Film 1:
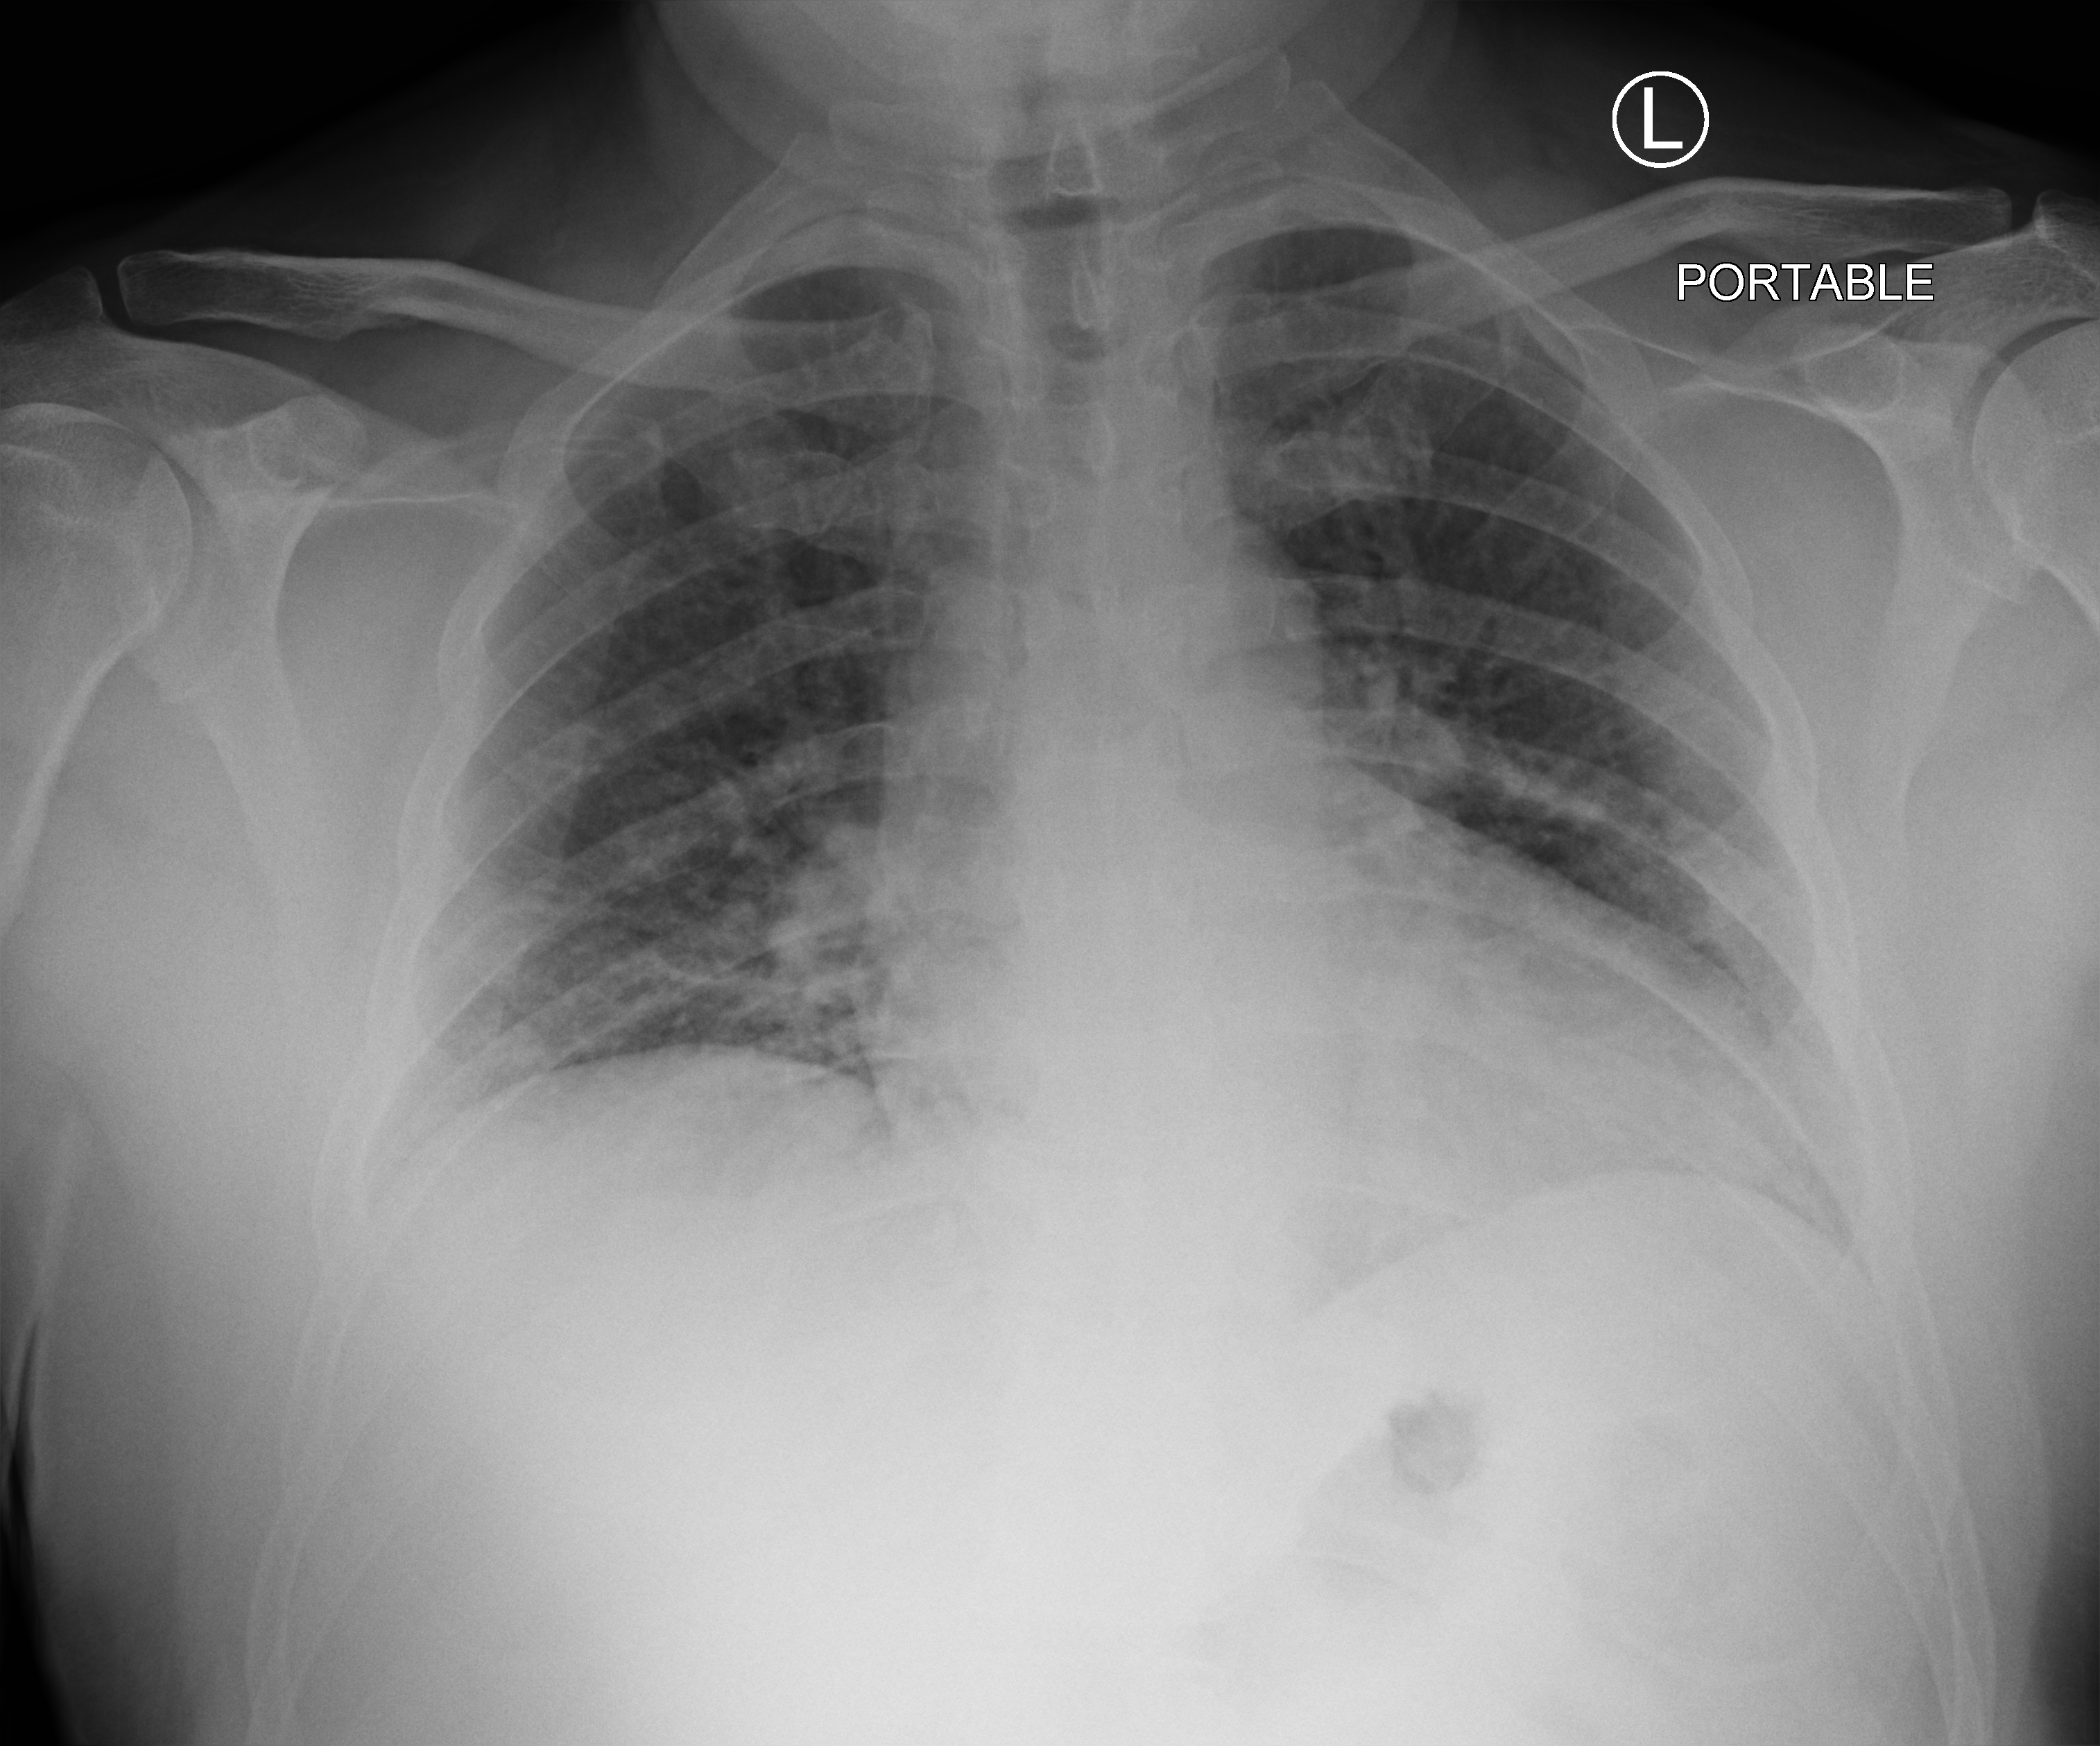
Frontal chest film.
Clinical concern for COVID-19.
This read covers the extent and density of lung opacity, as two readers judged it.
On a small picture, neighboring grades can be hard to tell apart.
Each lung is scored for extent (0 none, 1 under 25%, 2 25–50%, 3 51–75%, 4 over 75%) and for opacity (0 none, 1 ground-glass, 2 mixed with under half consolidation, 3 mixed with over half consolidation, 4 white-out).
Reader 1: extent right 1, left 1 (total 2); opacity right 1, left 1 (total 2).
Reader 2: extent right 0, left 0 (total 0); opacity right 0, left 0 (total 0).
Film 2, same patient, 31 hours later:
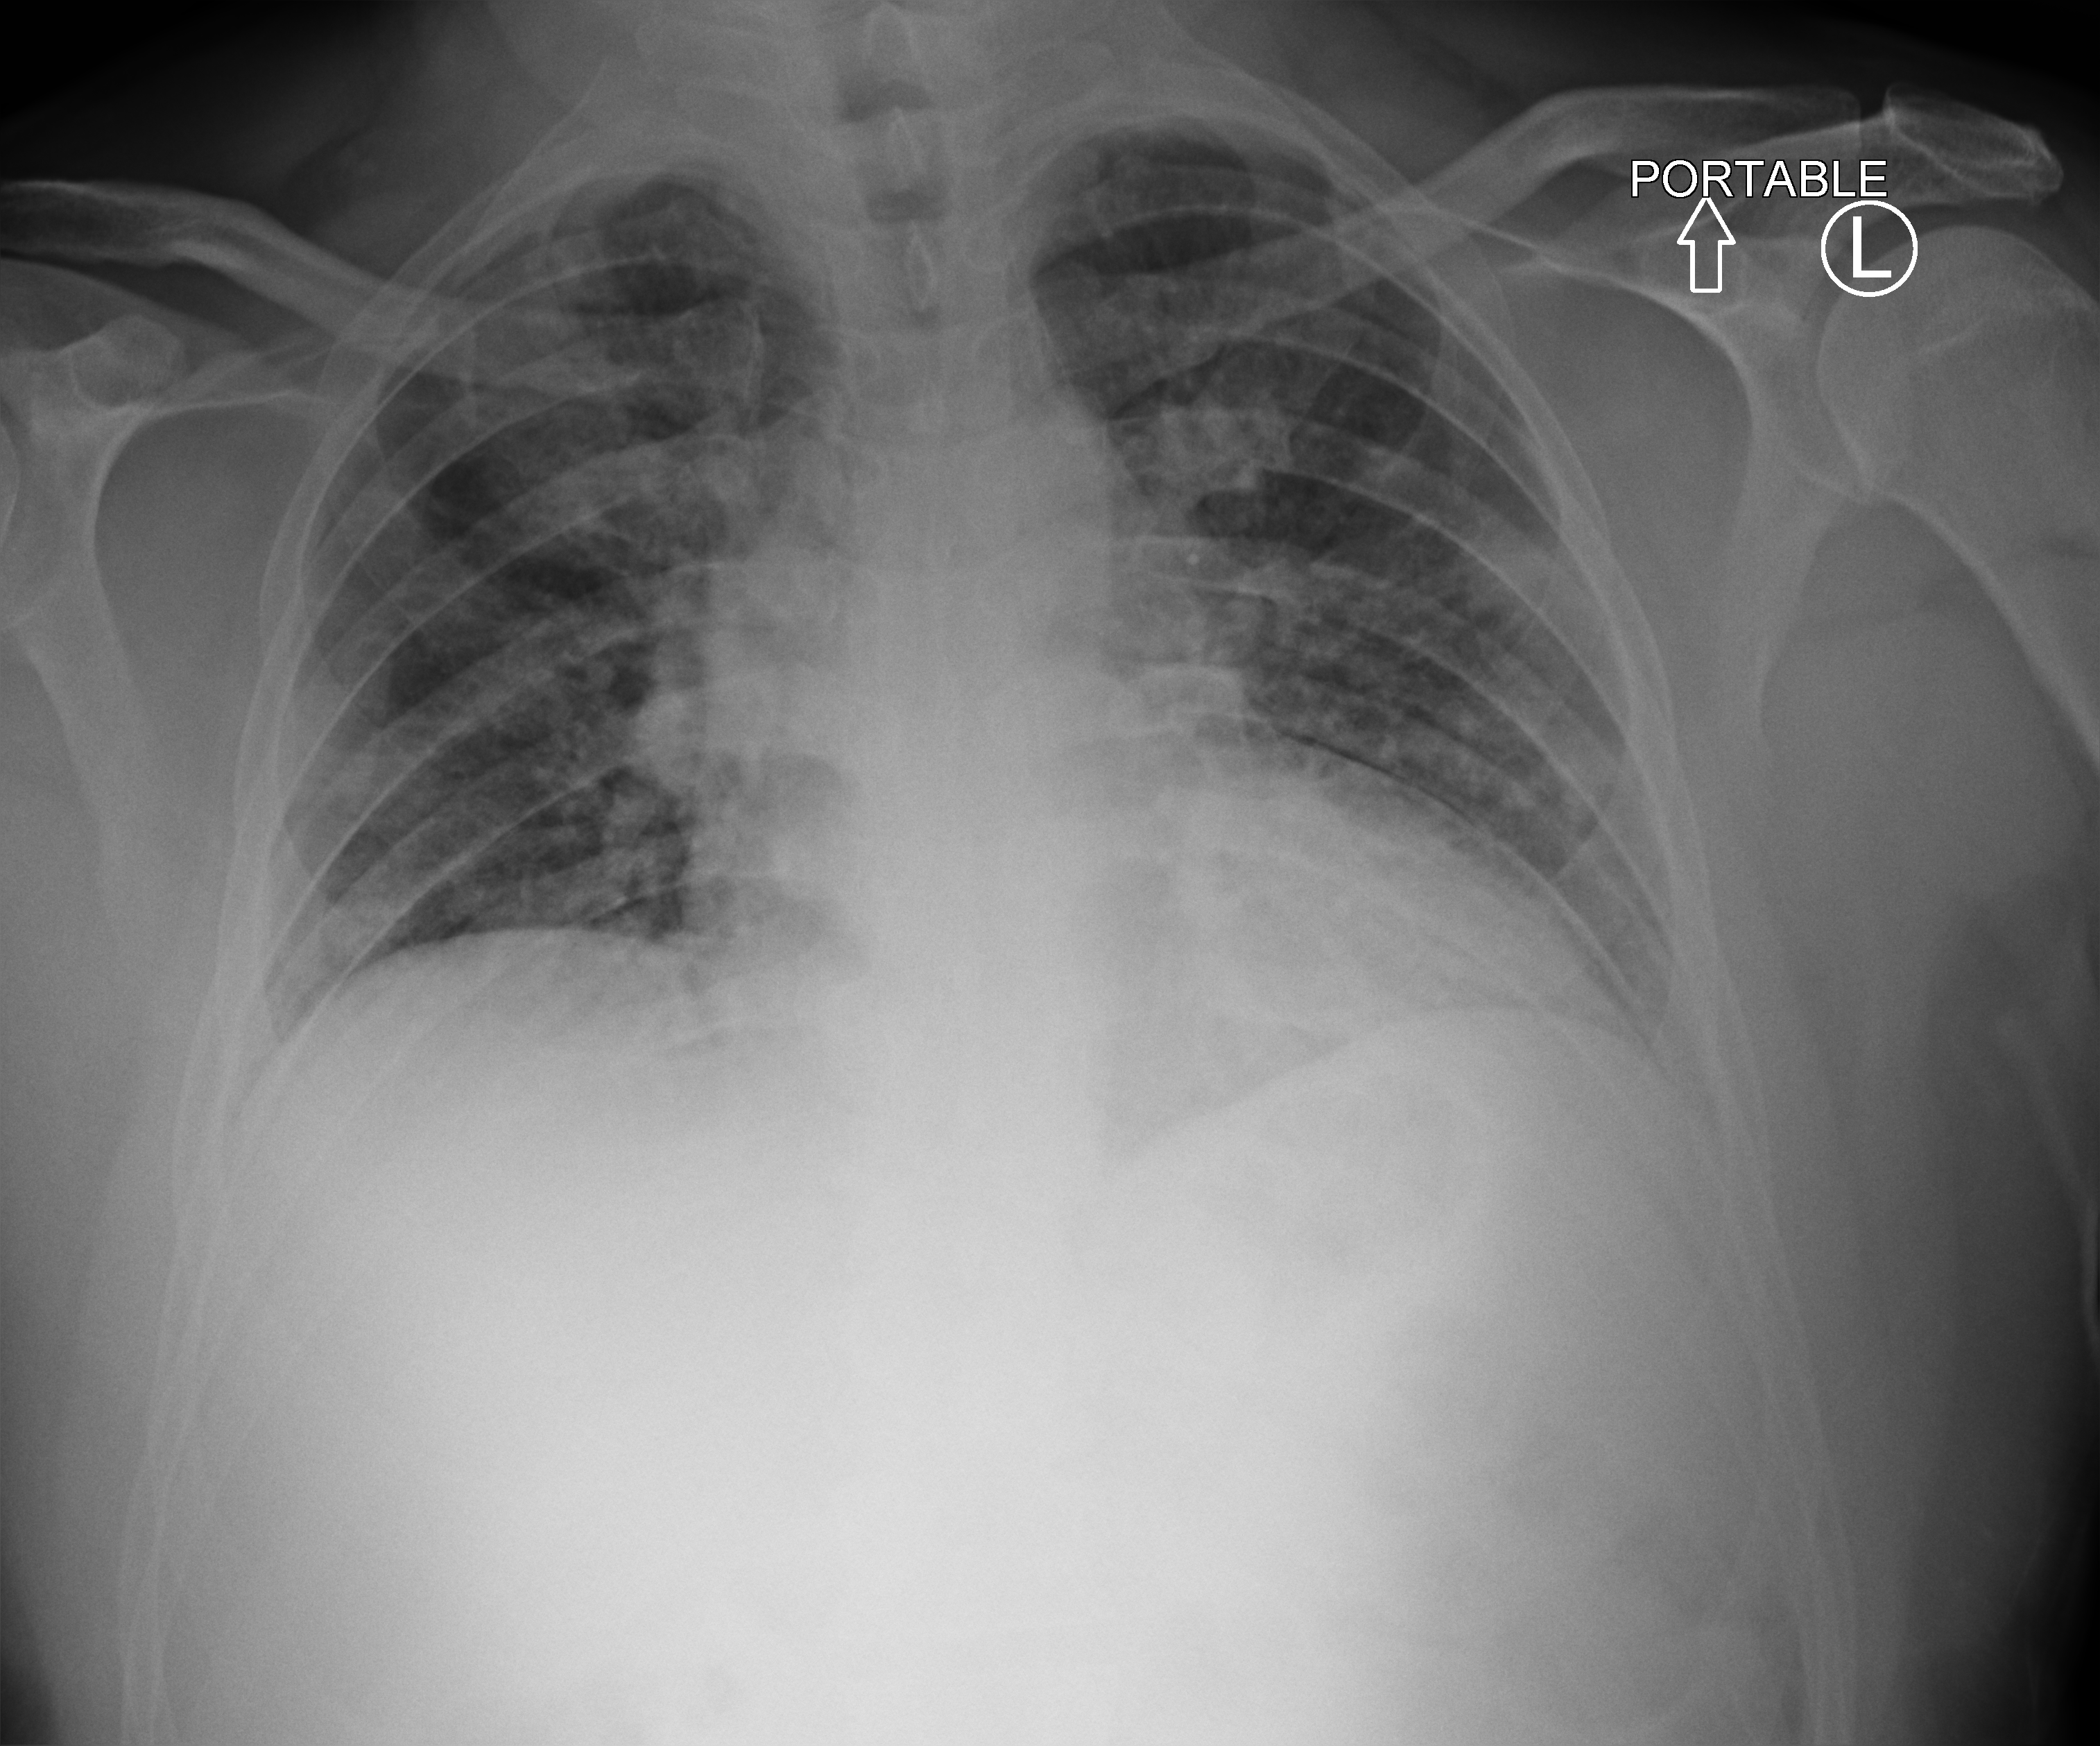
Reader 1: extent right 2, left 2 (total 4); opacity right 1, left 1 (total 2).
Reader 2: extent right 1, left 1 (total 2); opacity right 1, left 2 (total 3).
Mean total extent rose from 1 of 8 on the first film to 3 on the last.